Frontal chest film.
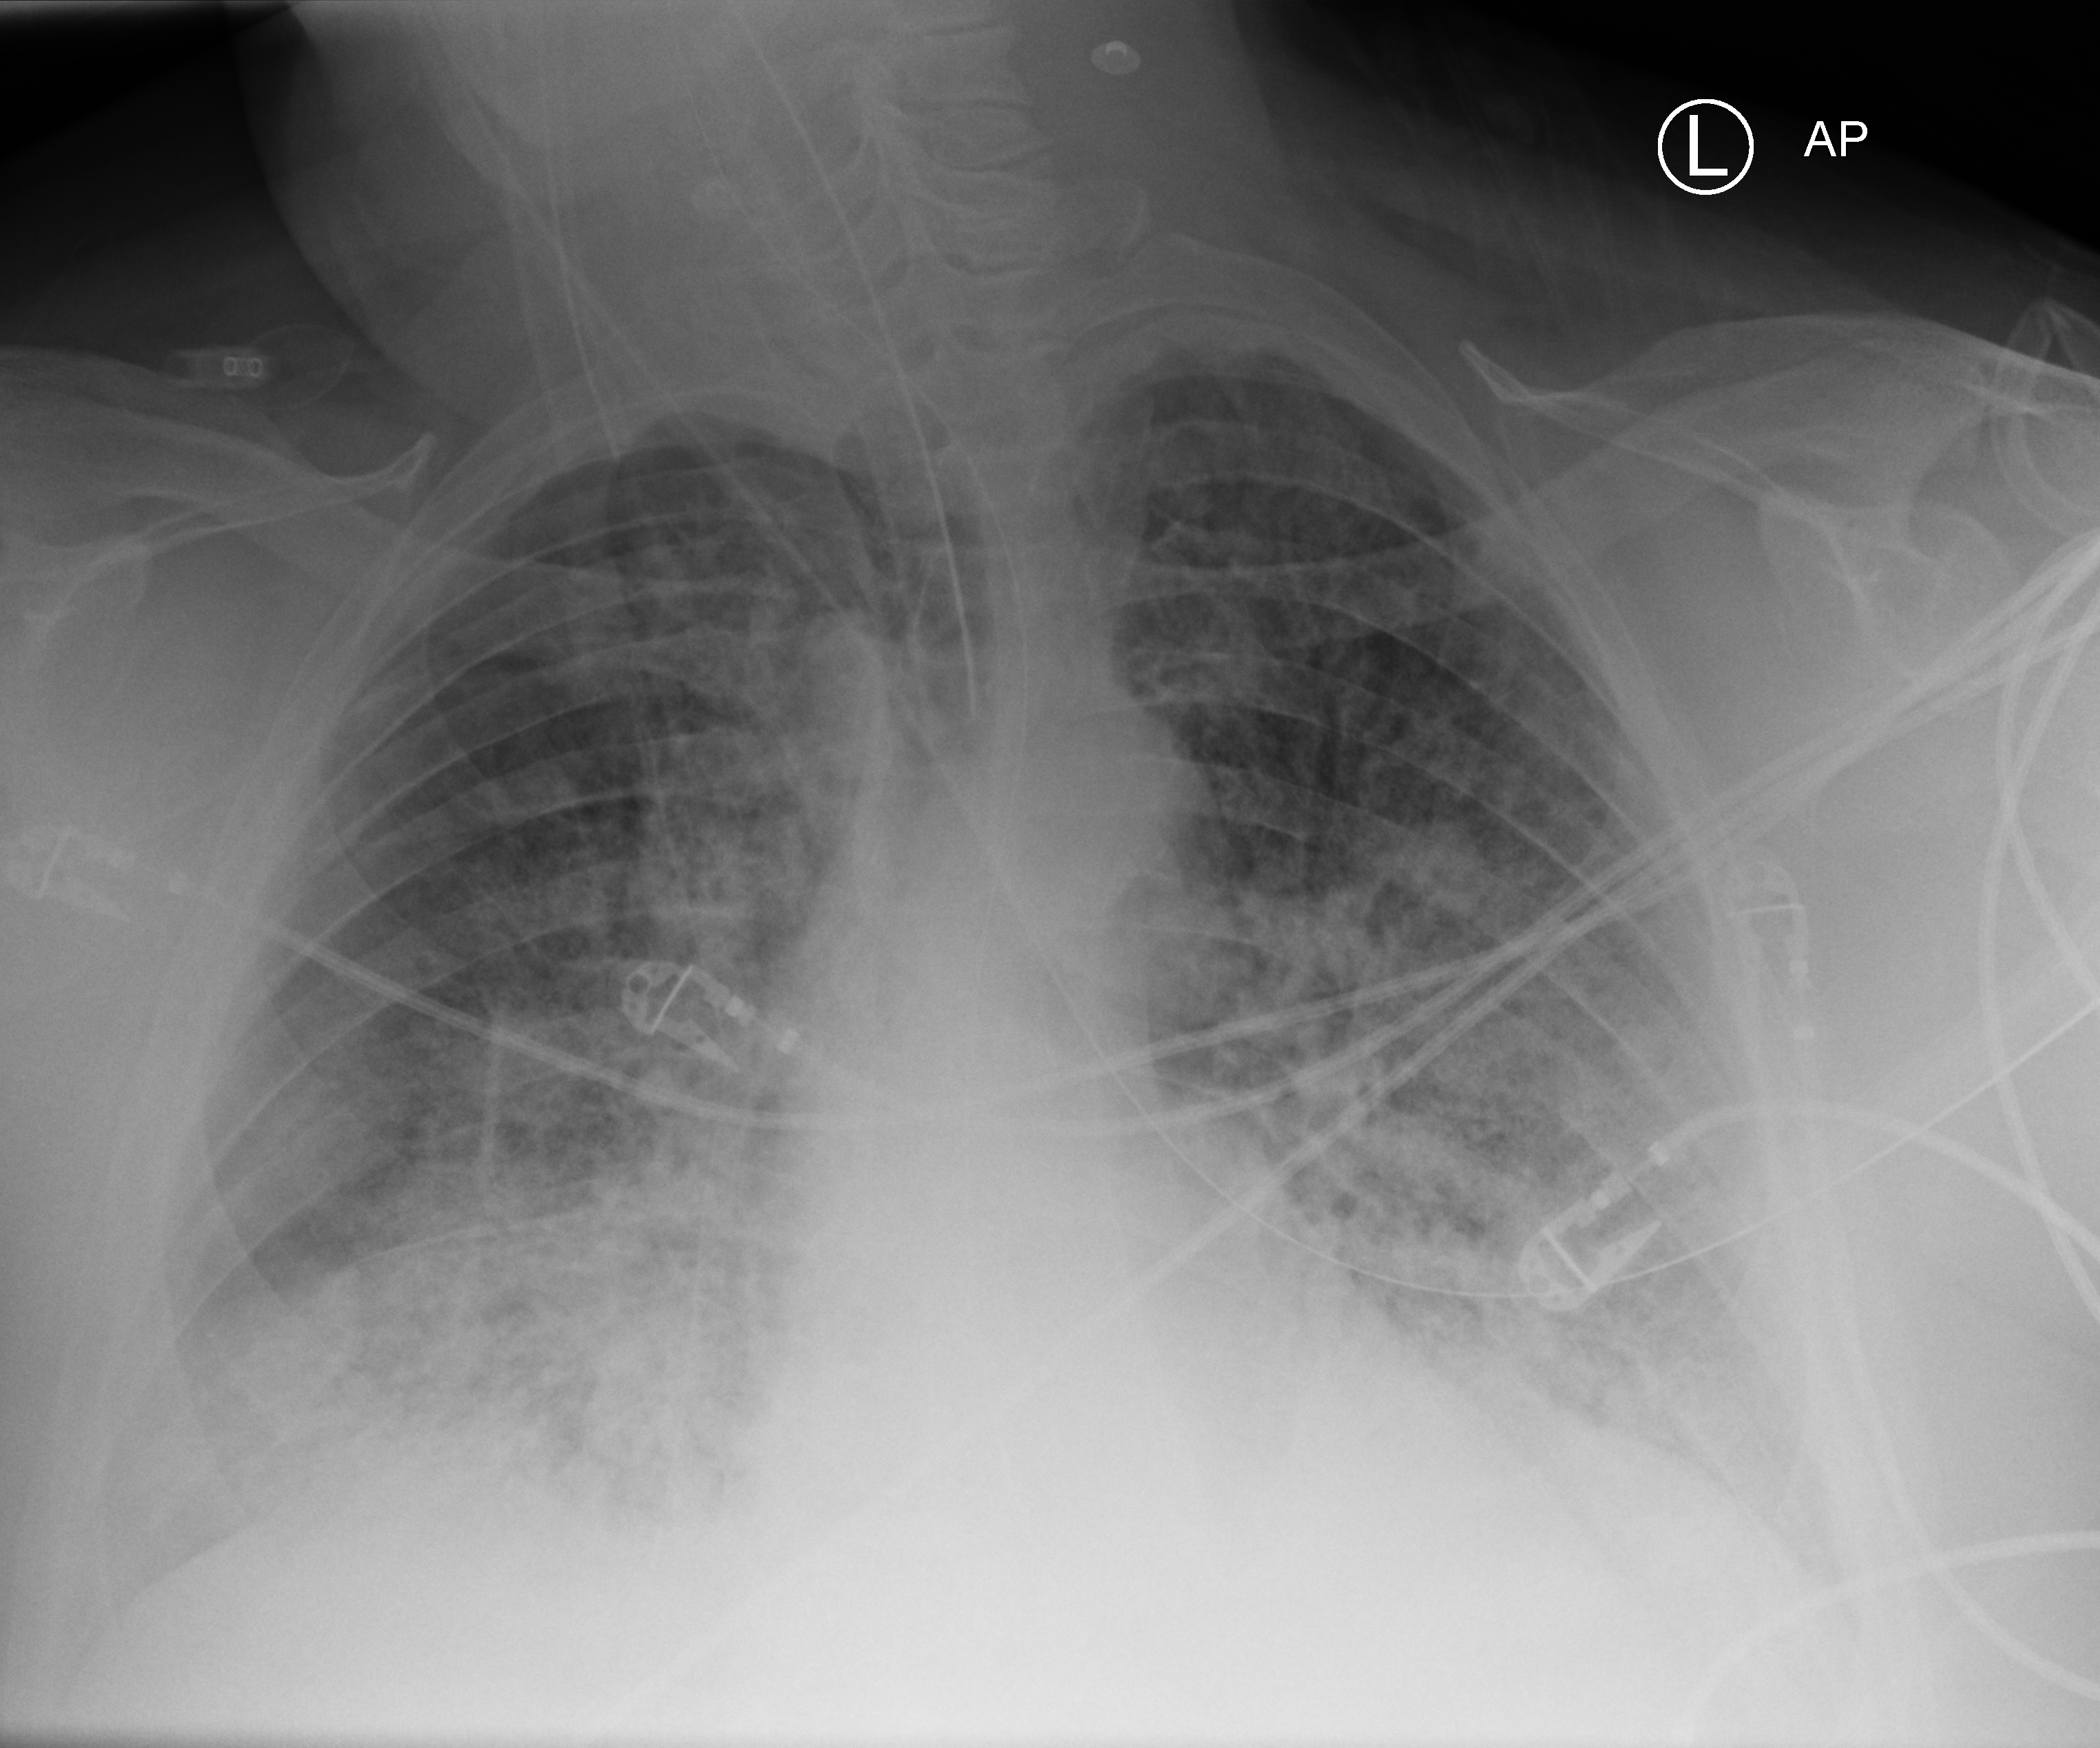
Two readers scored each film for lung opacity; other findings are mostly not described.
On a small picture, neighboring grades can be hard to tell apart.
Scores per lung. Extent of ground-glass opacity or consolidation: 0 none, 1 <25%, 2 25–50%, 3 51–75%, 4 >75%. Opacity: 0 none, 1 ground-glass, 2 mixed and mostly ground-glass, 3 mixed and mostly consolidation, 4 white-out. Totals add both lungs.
Reader 1: extent right 3, left 3 (total 6); opacity right 3, left 3 (total 6).
Reader 2: extent right 3, left 3 (total 6); opacity right 3, left 3 (total 6).